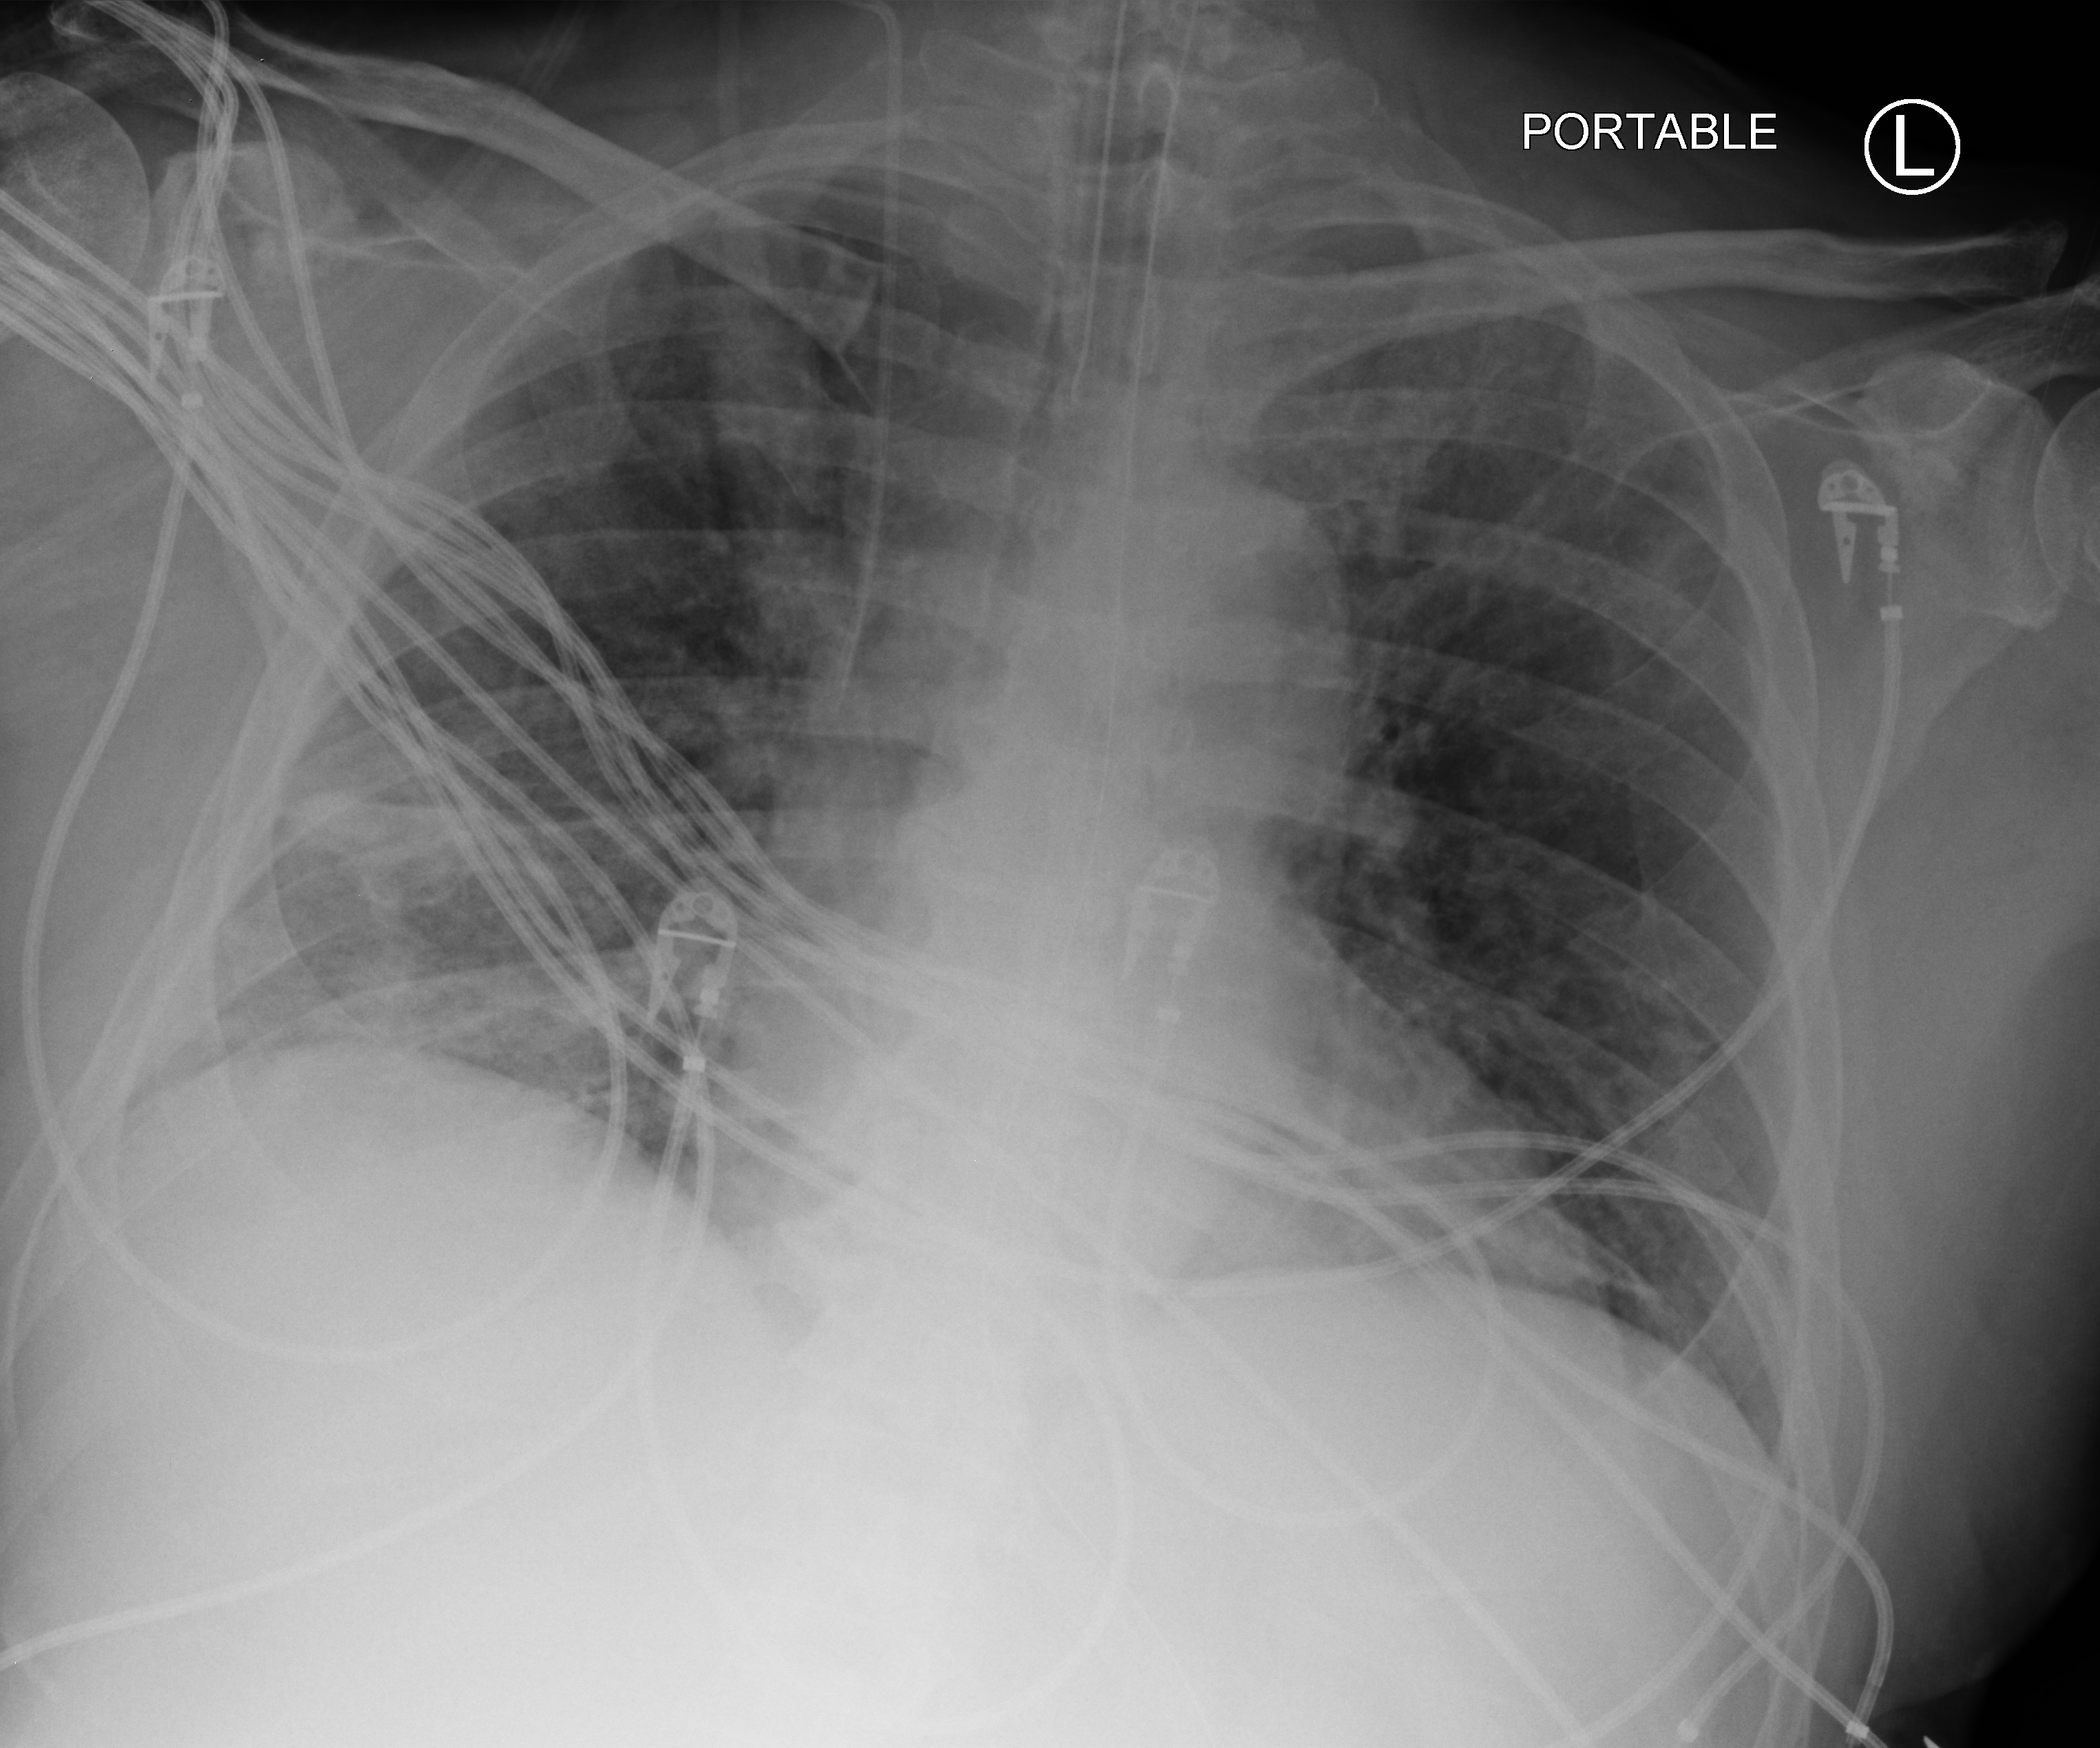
Chest X-ray, frontal view.
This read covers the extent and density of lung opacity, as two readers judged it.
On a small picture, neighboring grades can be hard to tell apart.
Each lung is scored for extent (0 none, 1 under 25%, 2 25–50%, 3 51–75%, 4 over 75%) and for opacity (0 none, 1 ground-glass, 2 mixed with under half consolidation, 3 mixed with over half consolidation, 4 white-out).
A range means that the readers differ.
Right lung extent 2, opacity 2; left lung extent 2, opacity 2. Mean totals: extent 4 of 8, opacity 4 of 8.